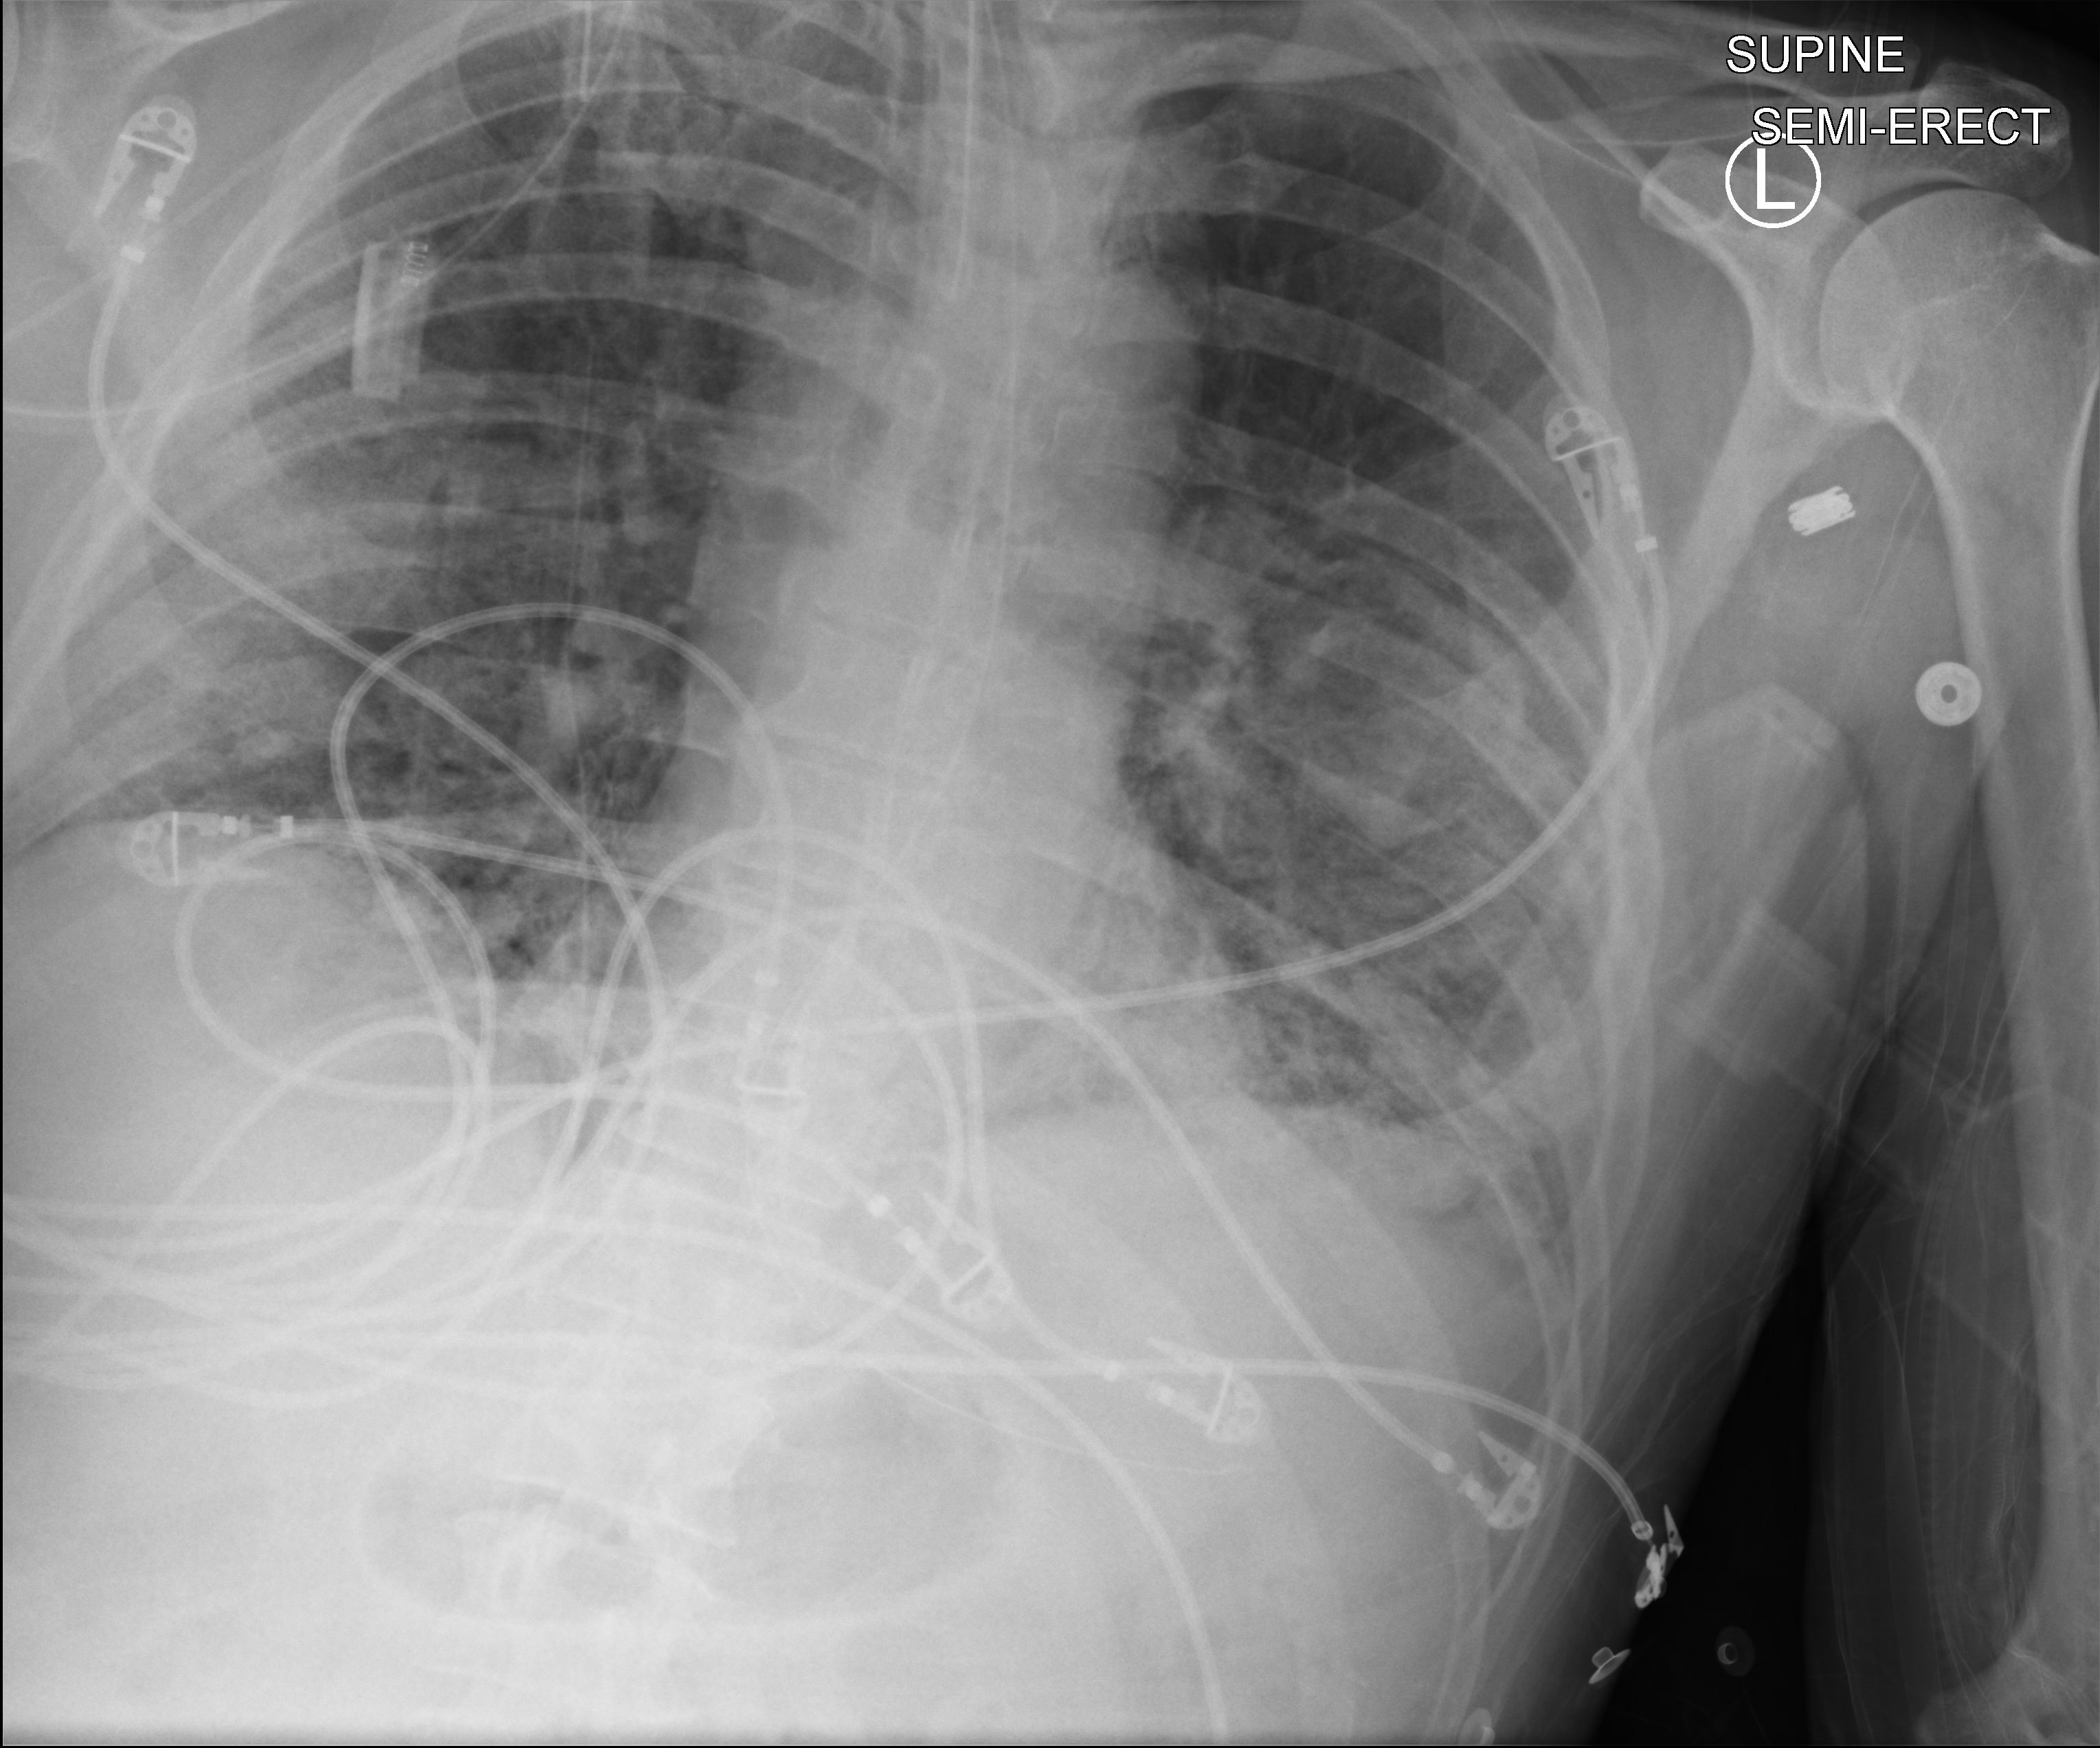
Chest X-ray, frontal view.
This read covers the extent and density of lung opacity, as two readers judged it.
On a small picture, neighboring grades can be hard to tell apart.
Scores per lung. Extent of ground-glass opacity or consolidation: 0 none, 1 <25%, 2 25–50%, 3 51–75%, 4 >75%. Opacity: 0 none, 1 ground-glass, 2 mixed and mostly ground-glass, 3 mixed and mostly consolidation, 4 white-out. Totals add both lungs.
{"reads": [{"right_extent": 3, "right_opacity": 1, "left_extent": 3, "left_opacity": 1}, {"right_extent": 3, "right_opacity": 2, "left_extent": 3, "left_opacity": 2}]}